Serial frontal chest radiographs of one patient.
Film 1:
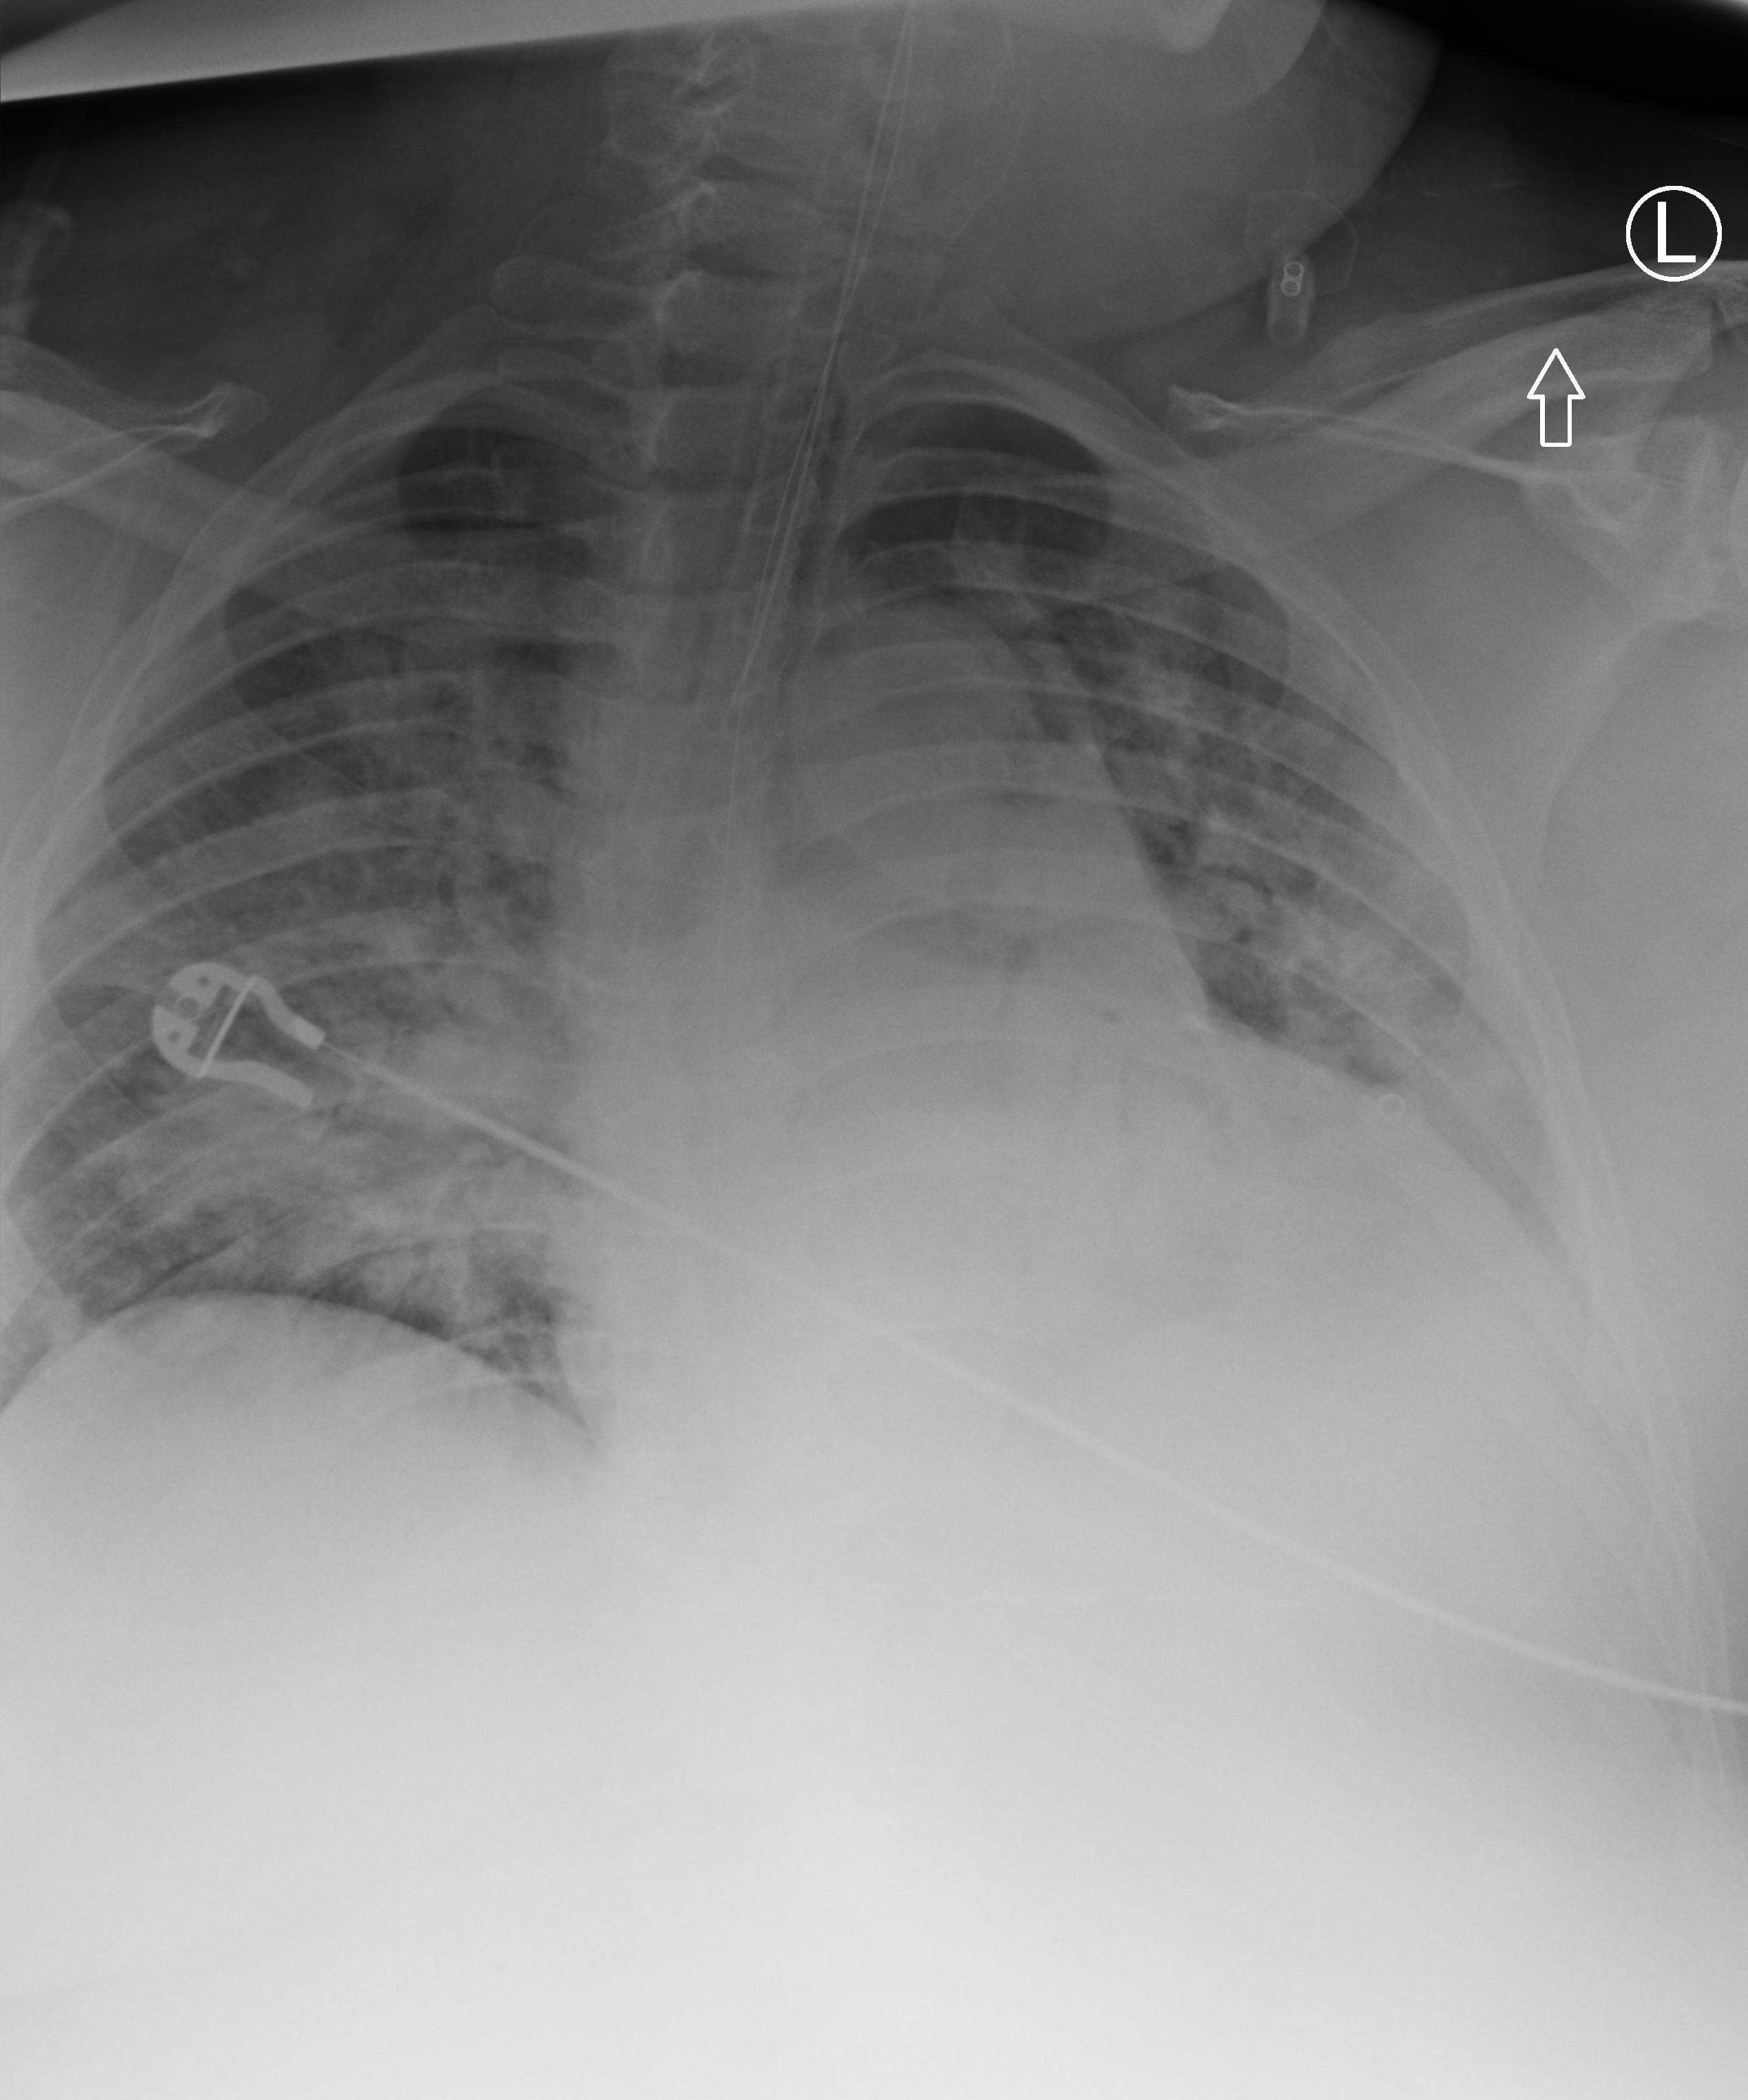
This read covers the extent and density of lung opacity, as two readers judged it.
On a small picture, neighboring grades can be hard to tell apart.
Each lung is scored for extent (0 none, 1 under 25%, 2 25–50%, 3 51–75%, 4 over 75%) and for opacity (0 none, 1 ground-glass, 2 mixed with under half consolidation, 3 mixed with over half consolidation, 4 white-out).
{"reads": [{"right_extent": 4, "right_opacity": 3, "left_extent": 4, "left_opacity": 3}, {"right_extent": 3, "right_opacity": 3, "left_extent": 3, "left_opacity": 3}]}
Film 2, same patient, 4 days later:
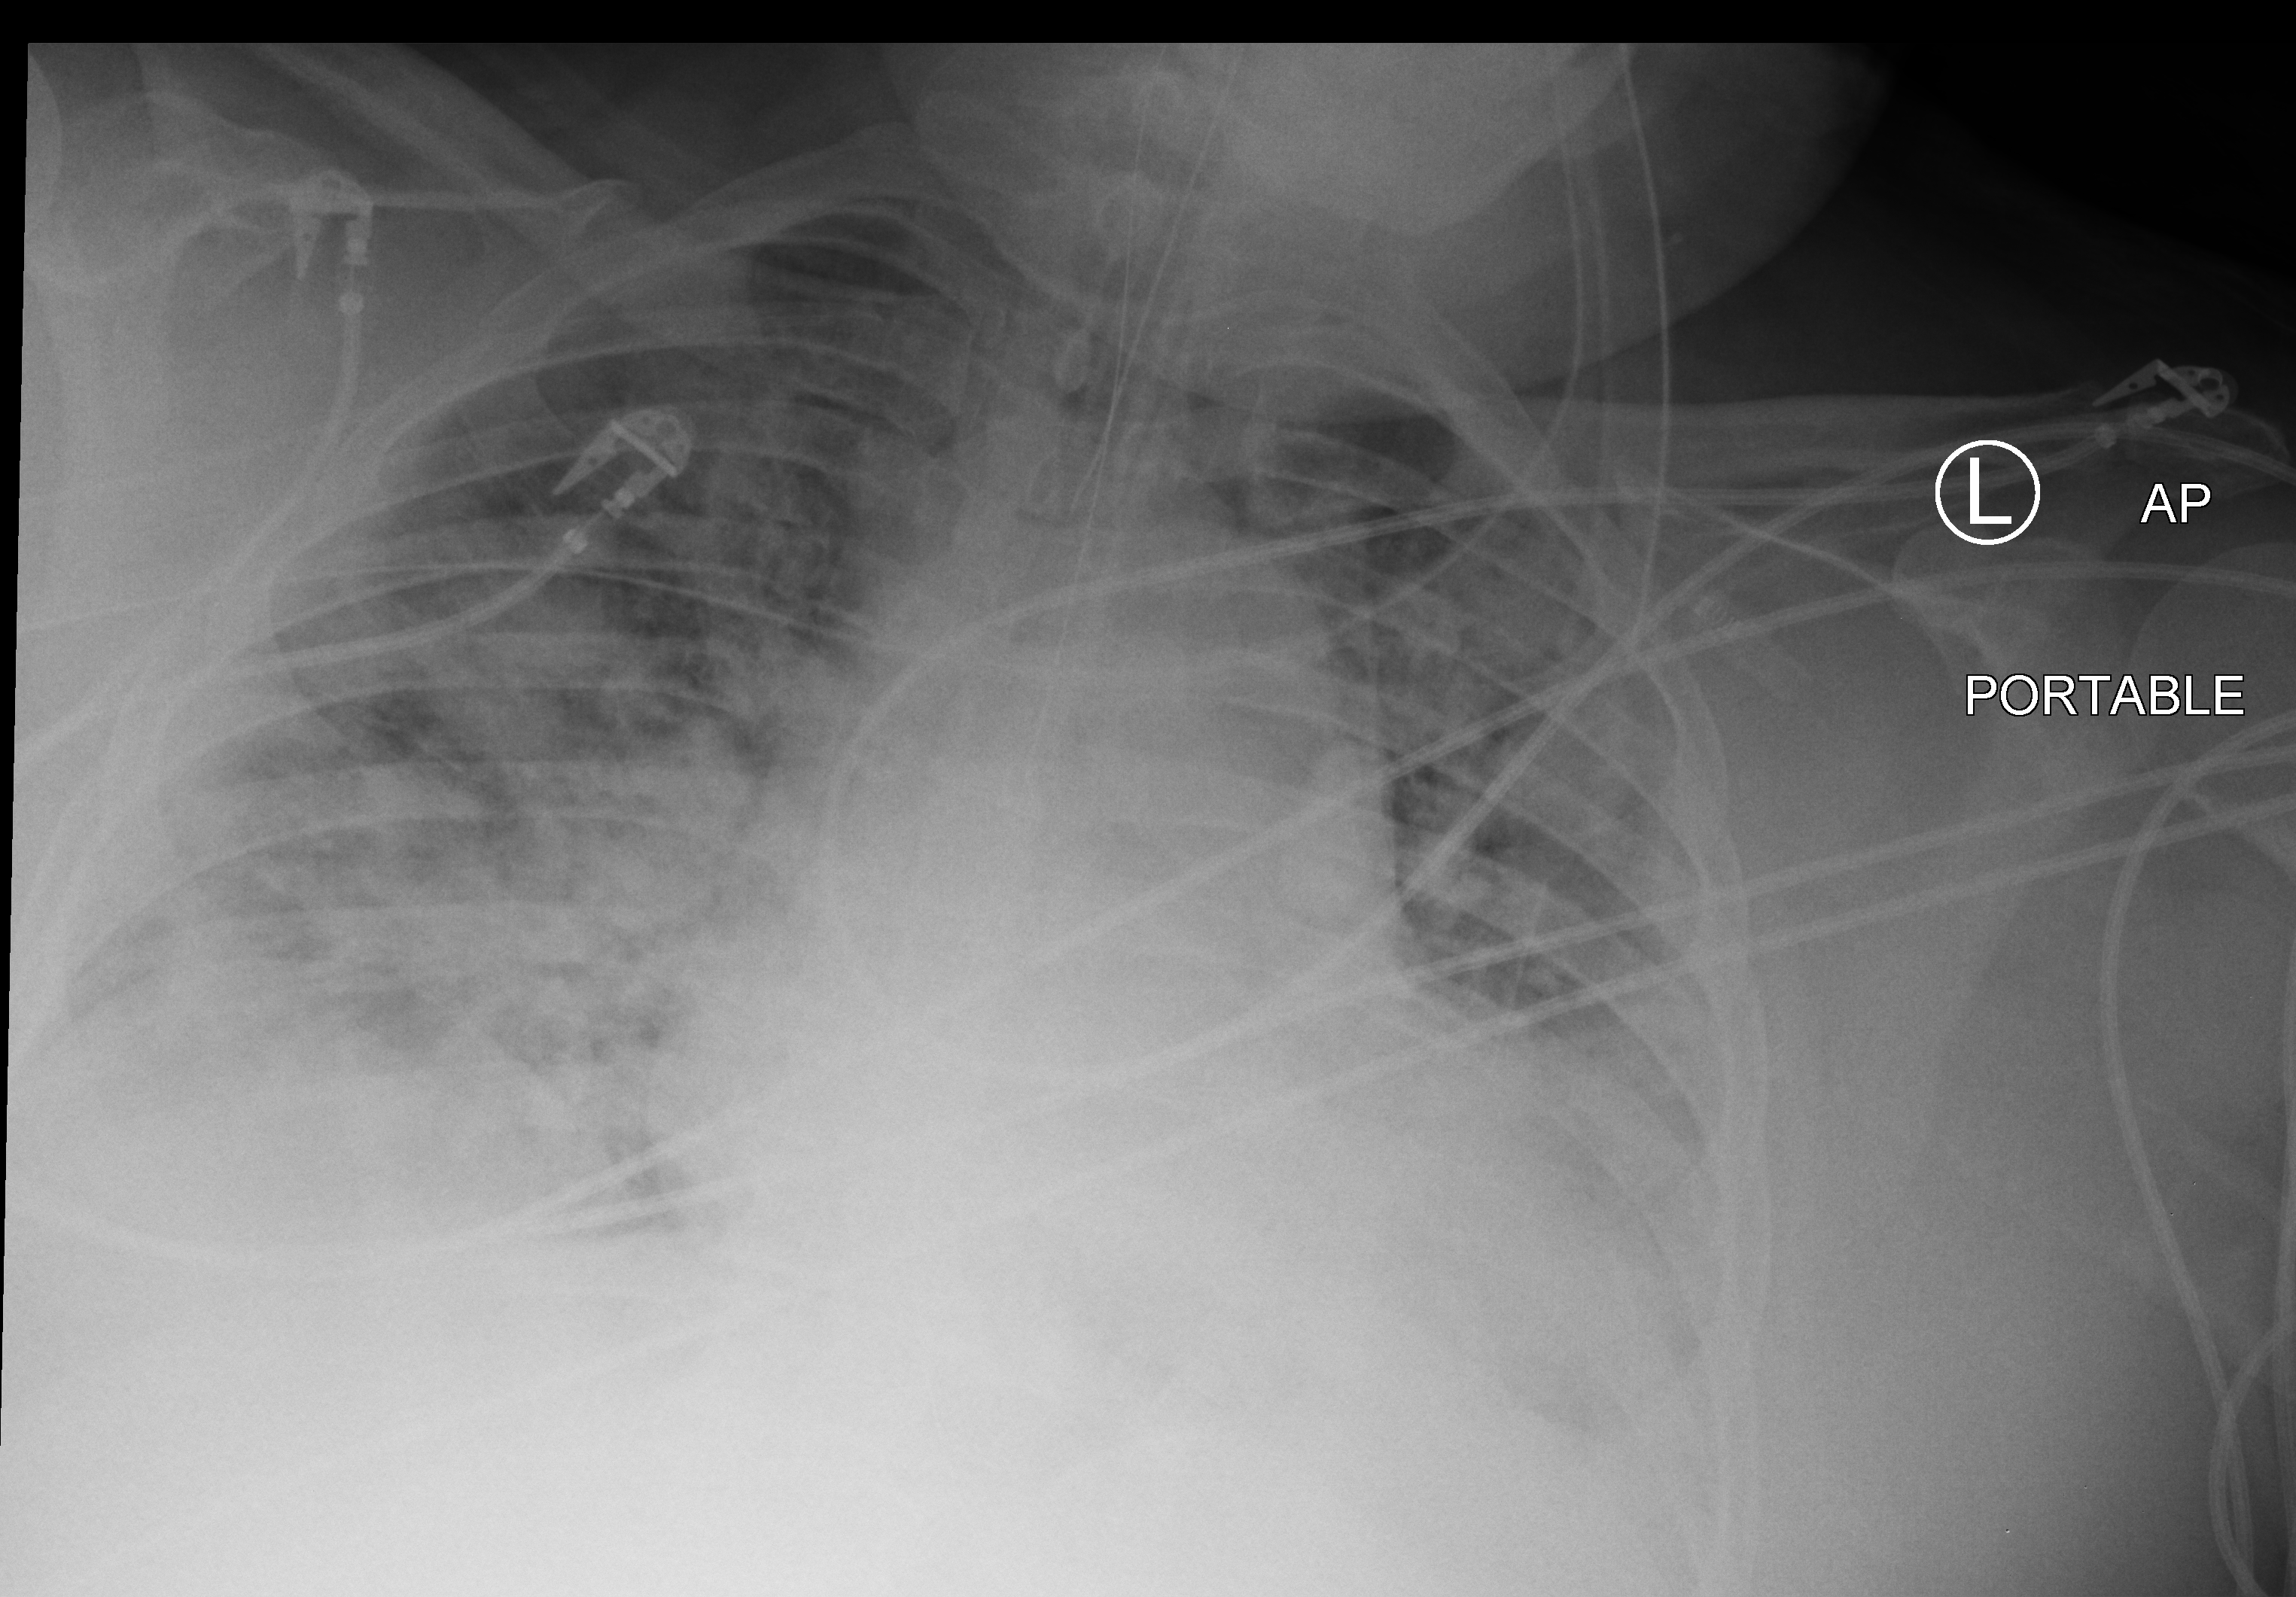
{"reads": [{"right_extent": 4, "right_opacity": 3, "left_extent": 4, "left_opacity": 3}, {"right_extent": 4, "right_opacity": 3, "left_extent": 4, "left_opacity": 3}]}
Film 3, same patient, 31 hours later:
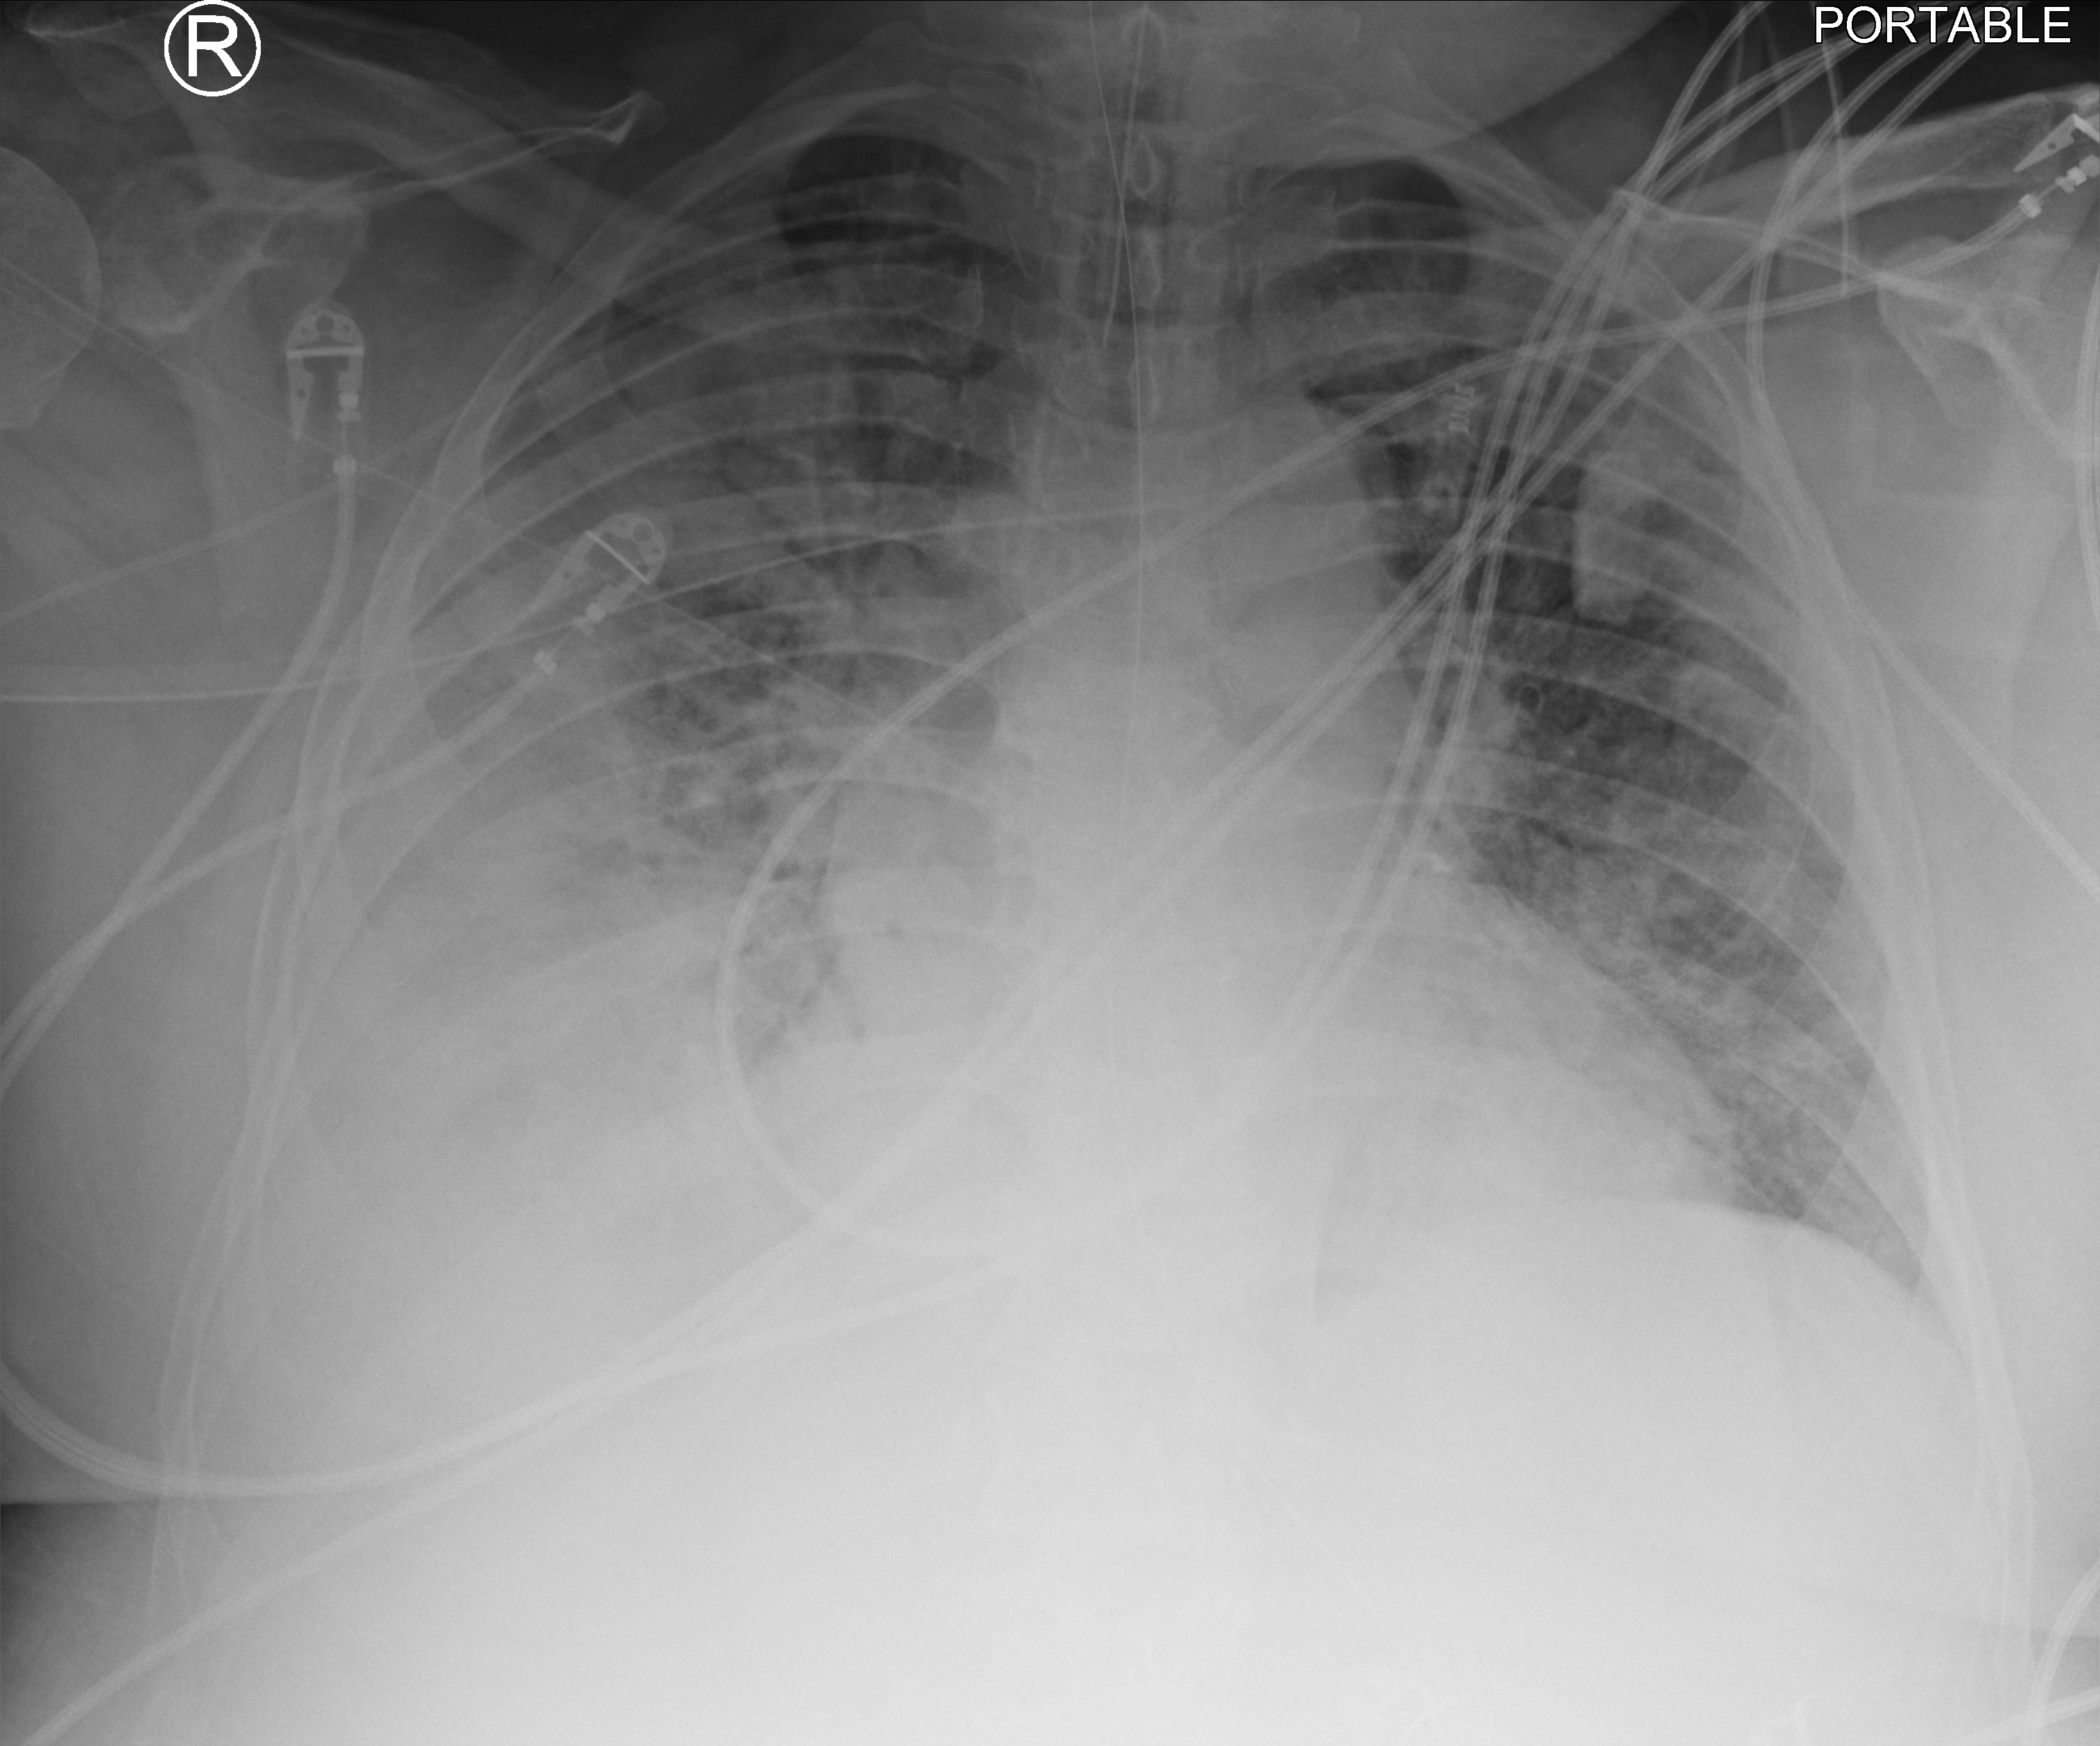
{"reads": [{"right_extent": 4, "right_opacity": 3, "left_extent": 4, "left_opacity": 2}, {"right_extent": 4, "right_opacity": 4, "left_extent": 4, "left_opacity": 3}]}
Mean total extent rose from 7 of 8 on the first film to 8 on the last.